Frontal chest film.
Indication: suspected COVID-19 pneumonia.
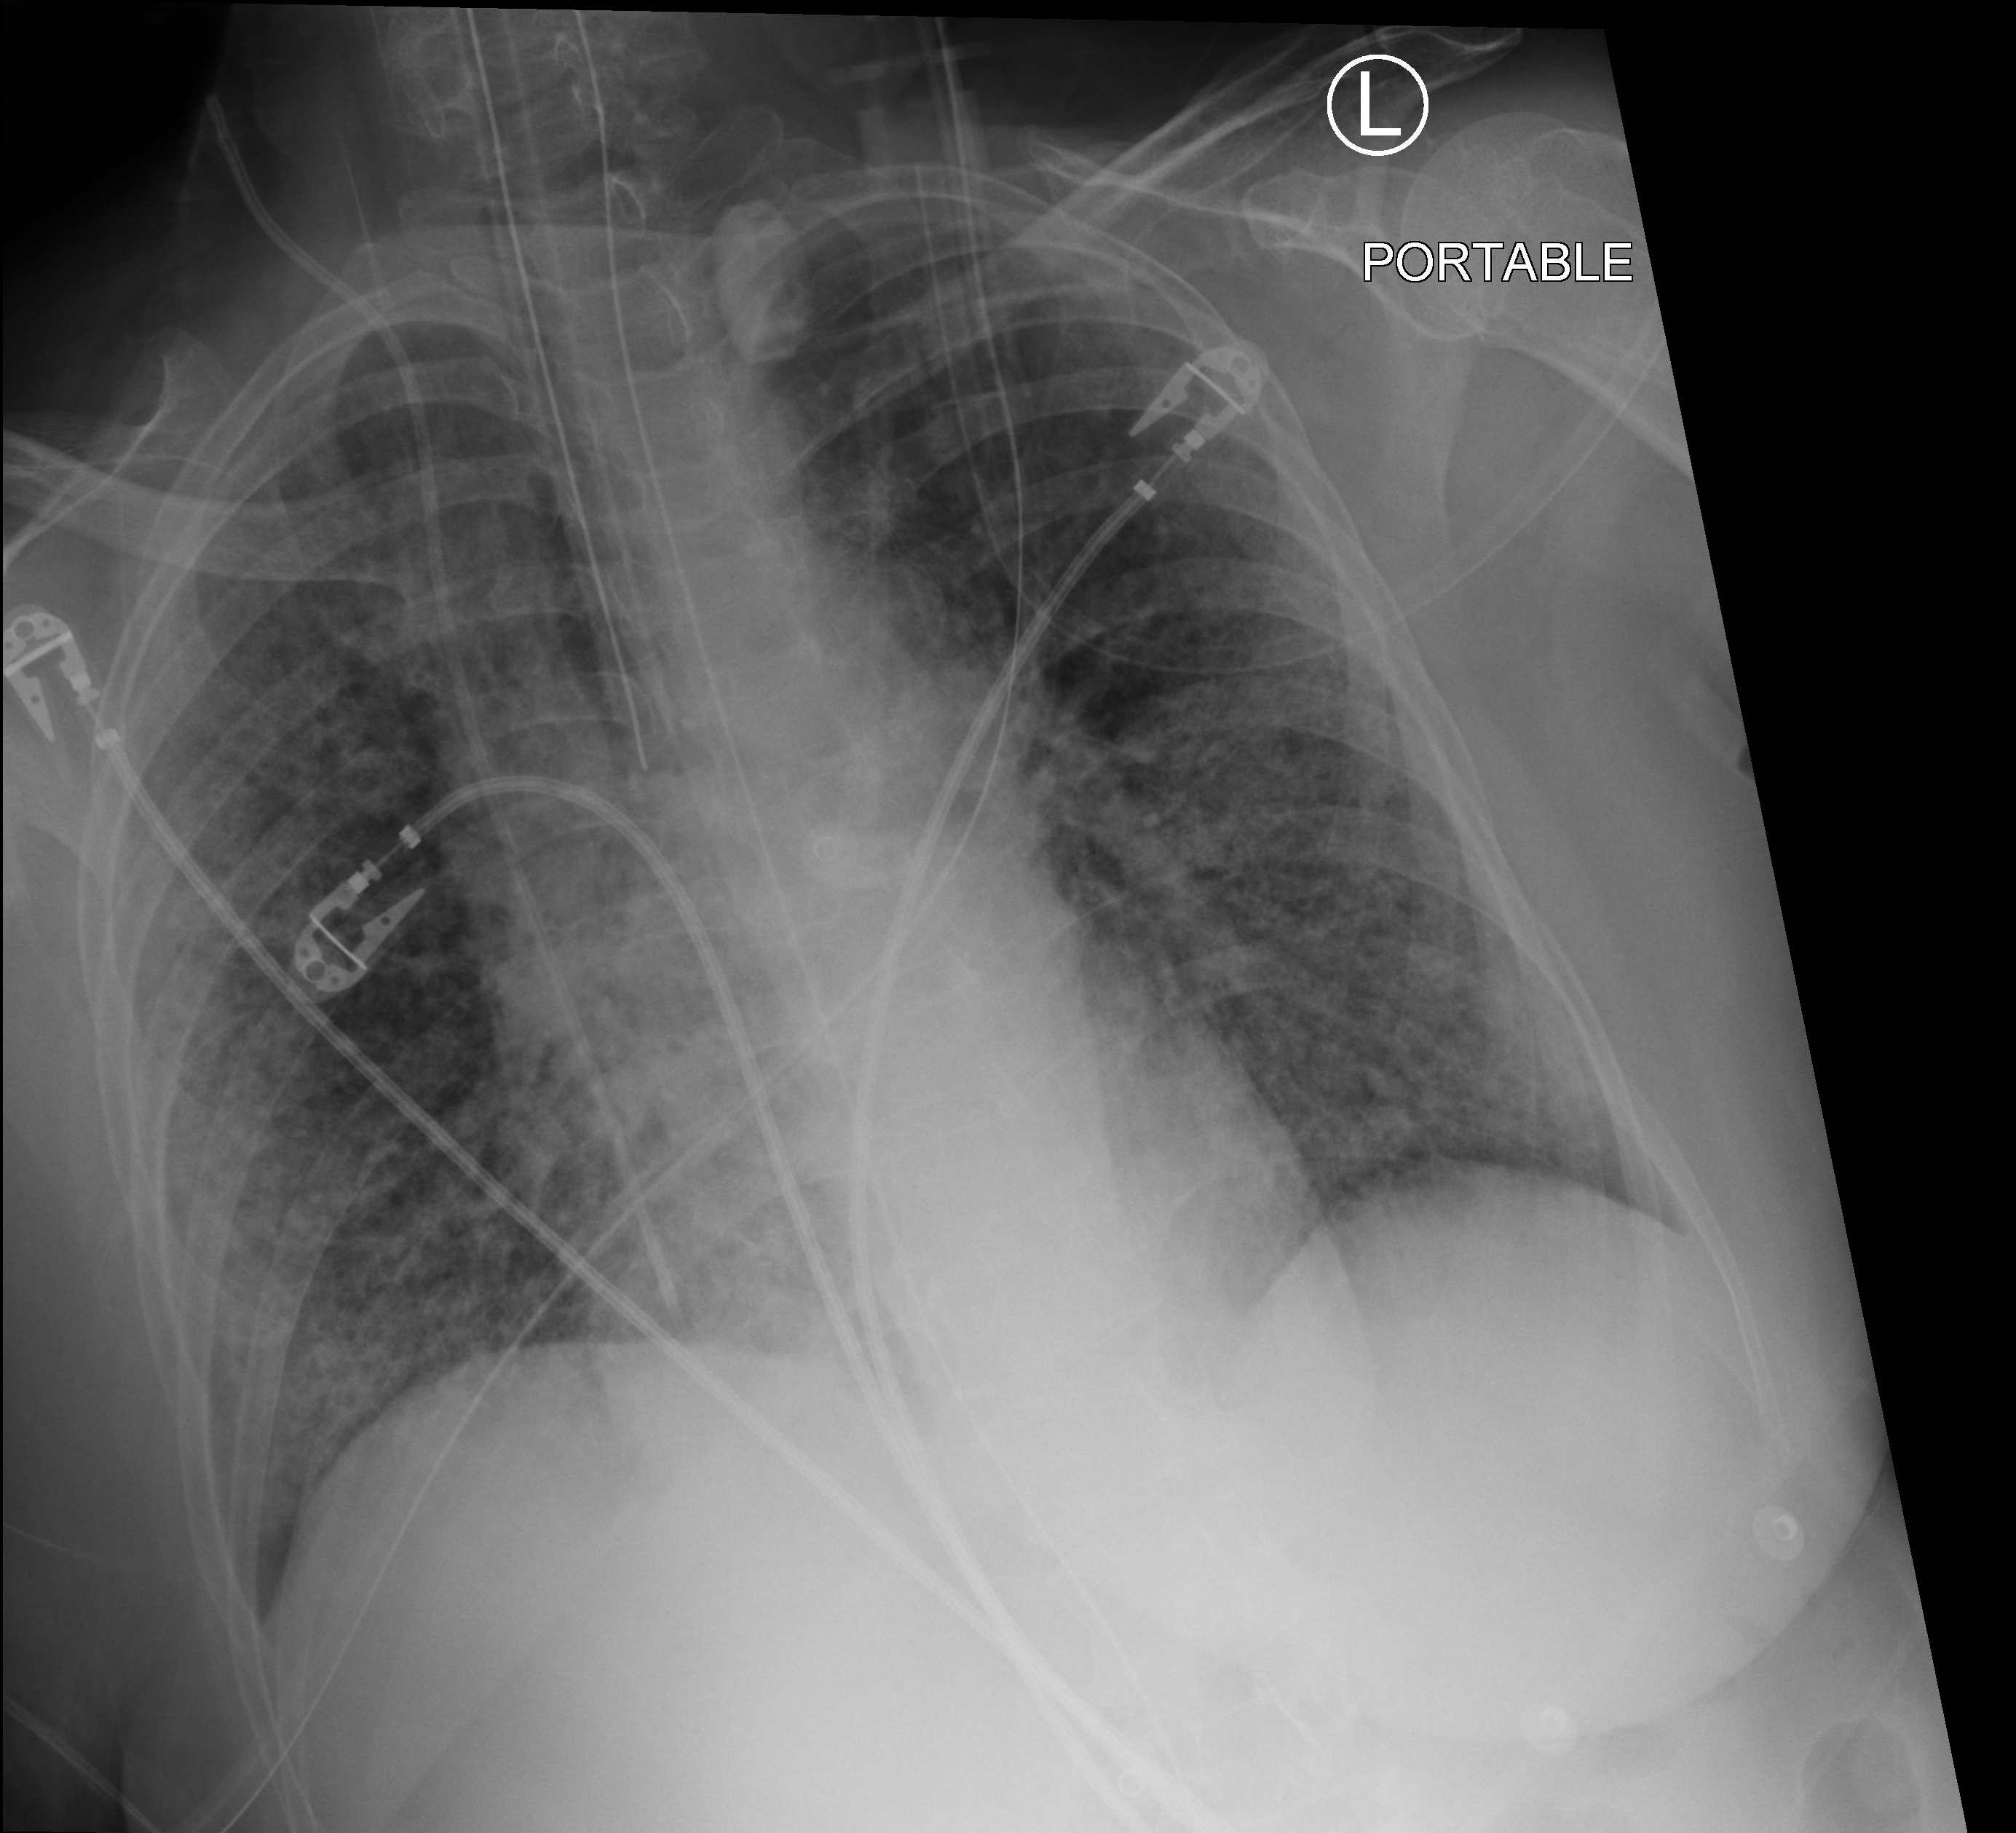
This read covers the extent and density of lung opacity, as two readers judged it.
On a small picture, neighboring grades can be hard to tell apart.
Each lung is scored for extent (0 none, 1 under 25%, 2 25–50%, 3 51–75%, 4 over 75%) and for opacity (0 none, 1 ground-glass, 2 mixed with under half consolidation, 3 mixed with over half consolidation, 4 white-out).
Reader 1: extent right 4, left 3 (total 7); opacity right 3, left 3 (total 6).
Reader 2: extent right 4, left 3 (total 7); opacity right 2, left 2 (total 4).